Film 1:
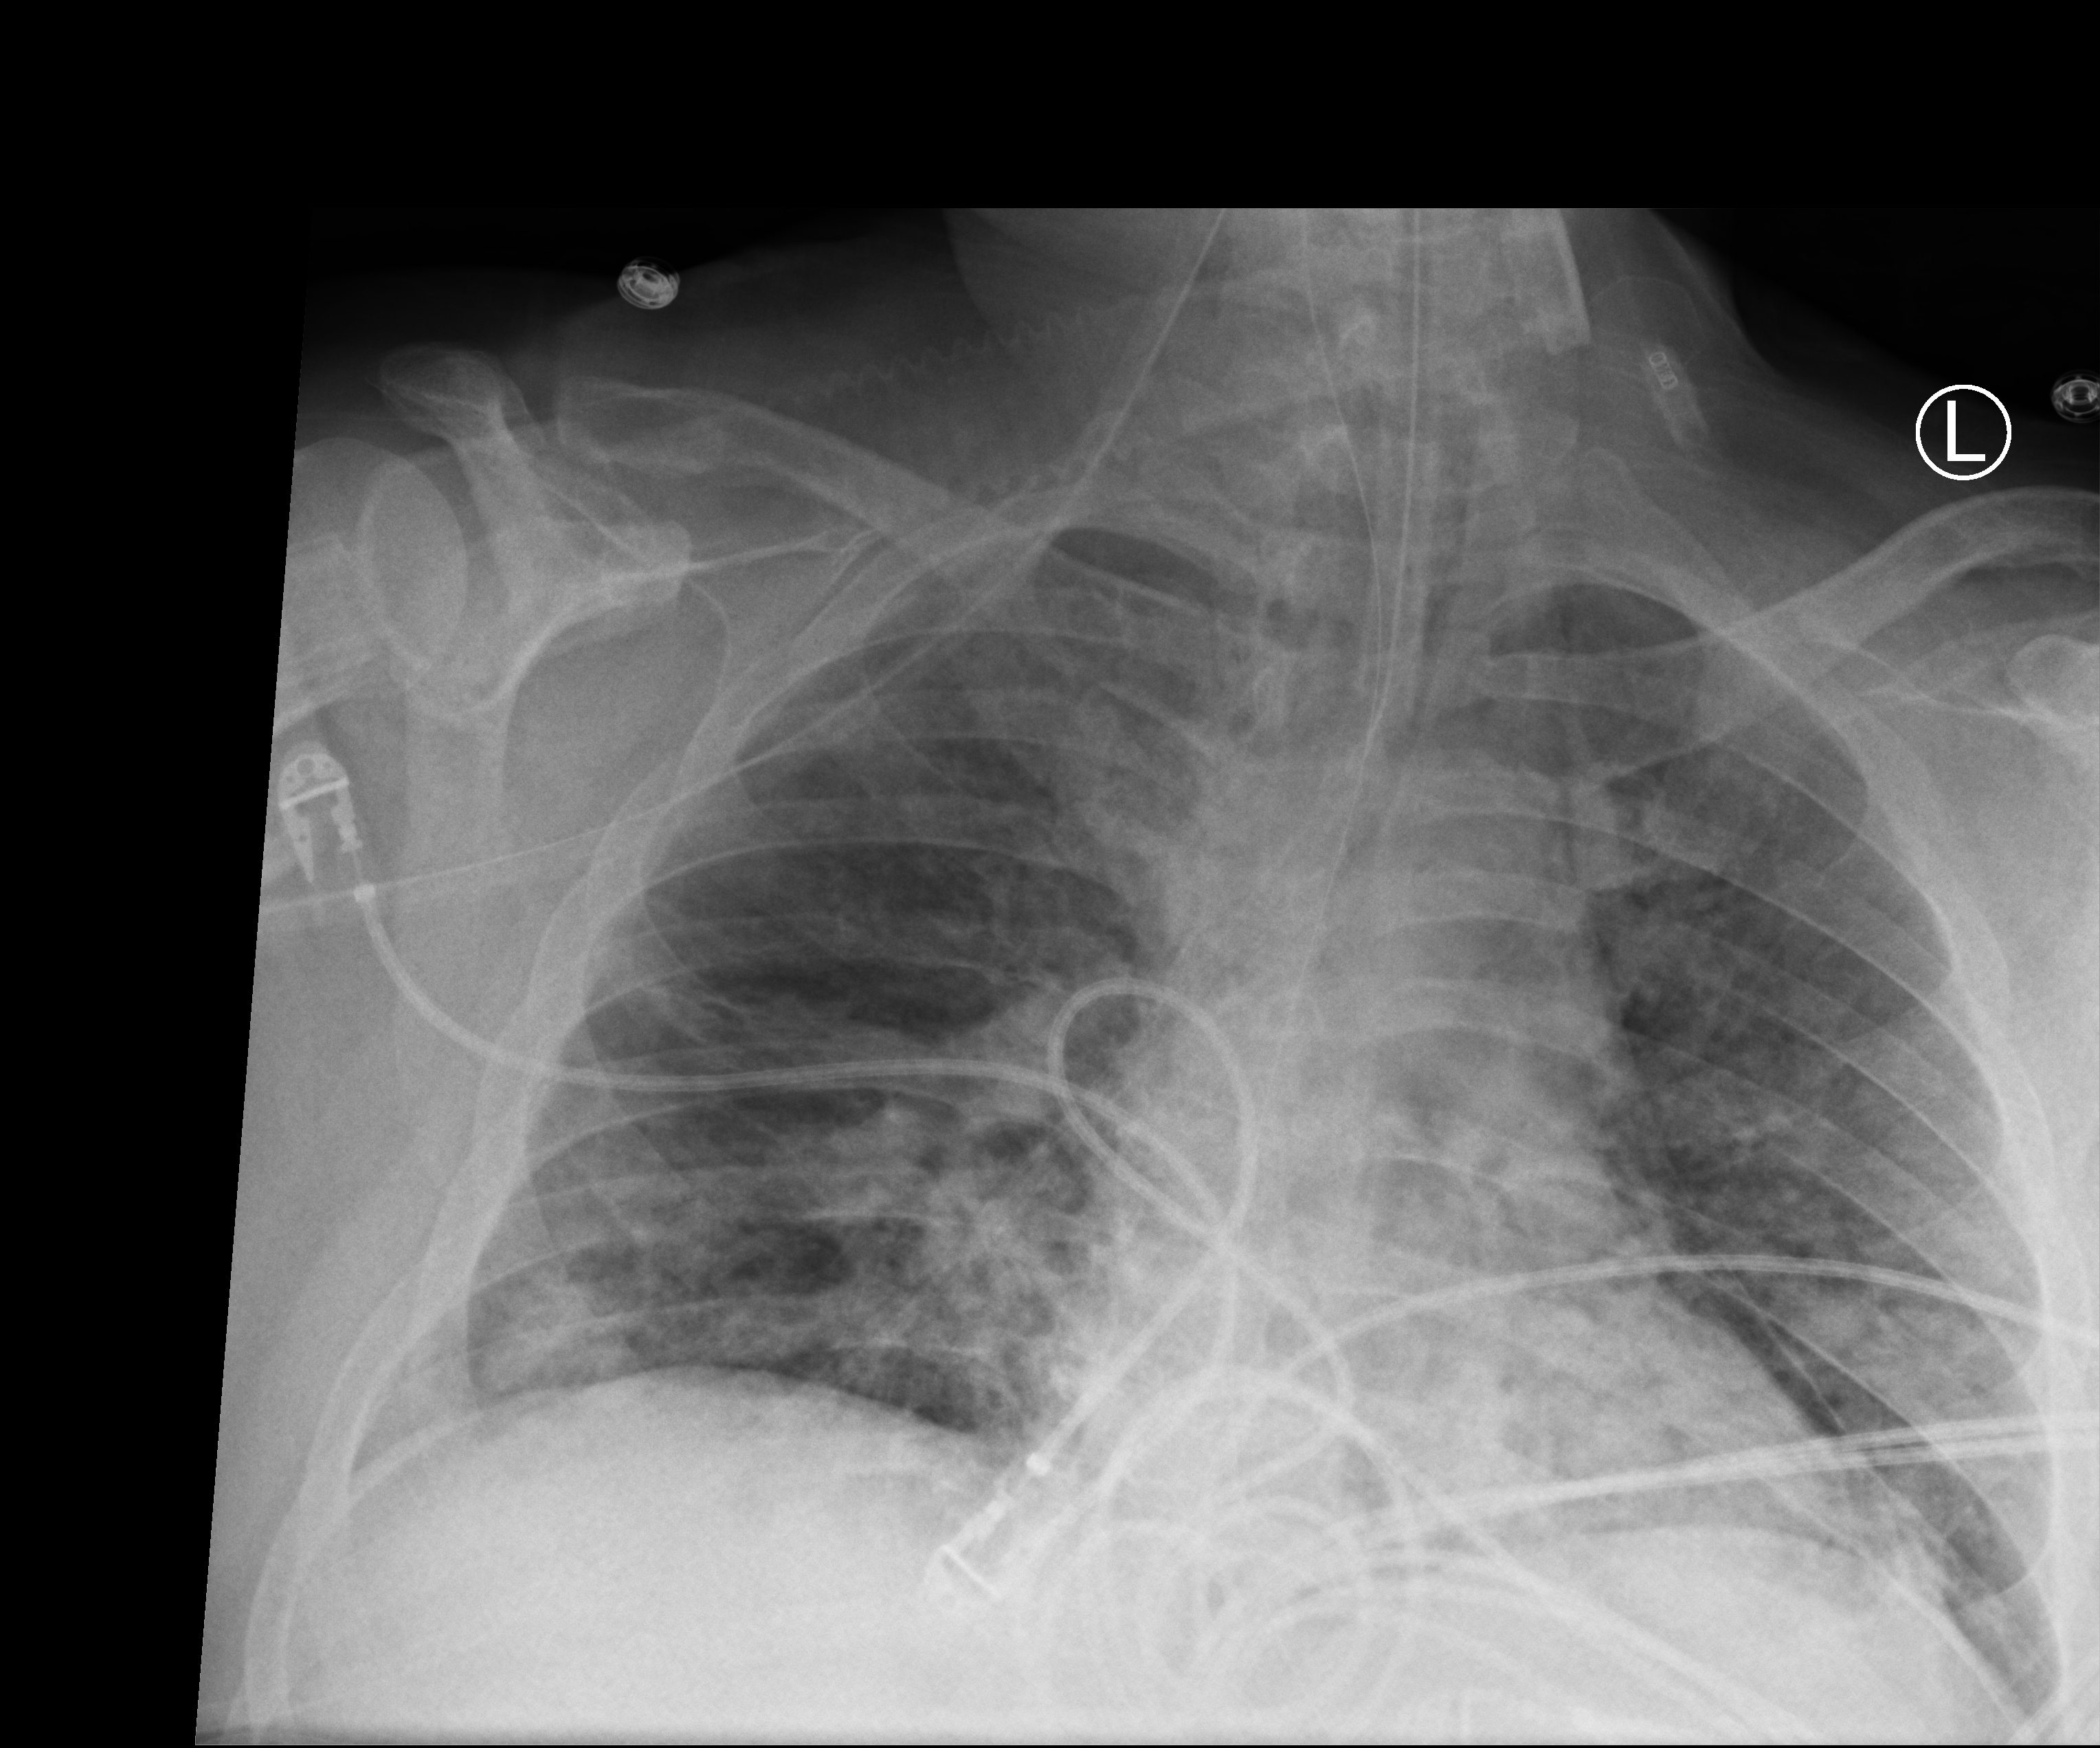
Frontal chest film.
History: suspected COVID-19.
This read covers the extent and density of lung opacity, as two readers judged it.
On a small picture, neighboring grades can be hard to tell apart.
Right lung: mixed opacity, mostly ground-glass, involving 51–100% (readers differ). Left lung: mixed opacity, mostly ground-glass, involving over 75%.
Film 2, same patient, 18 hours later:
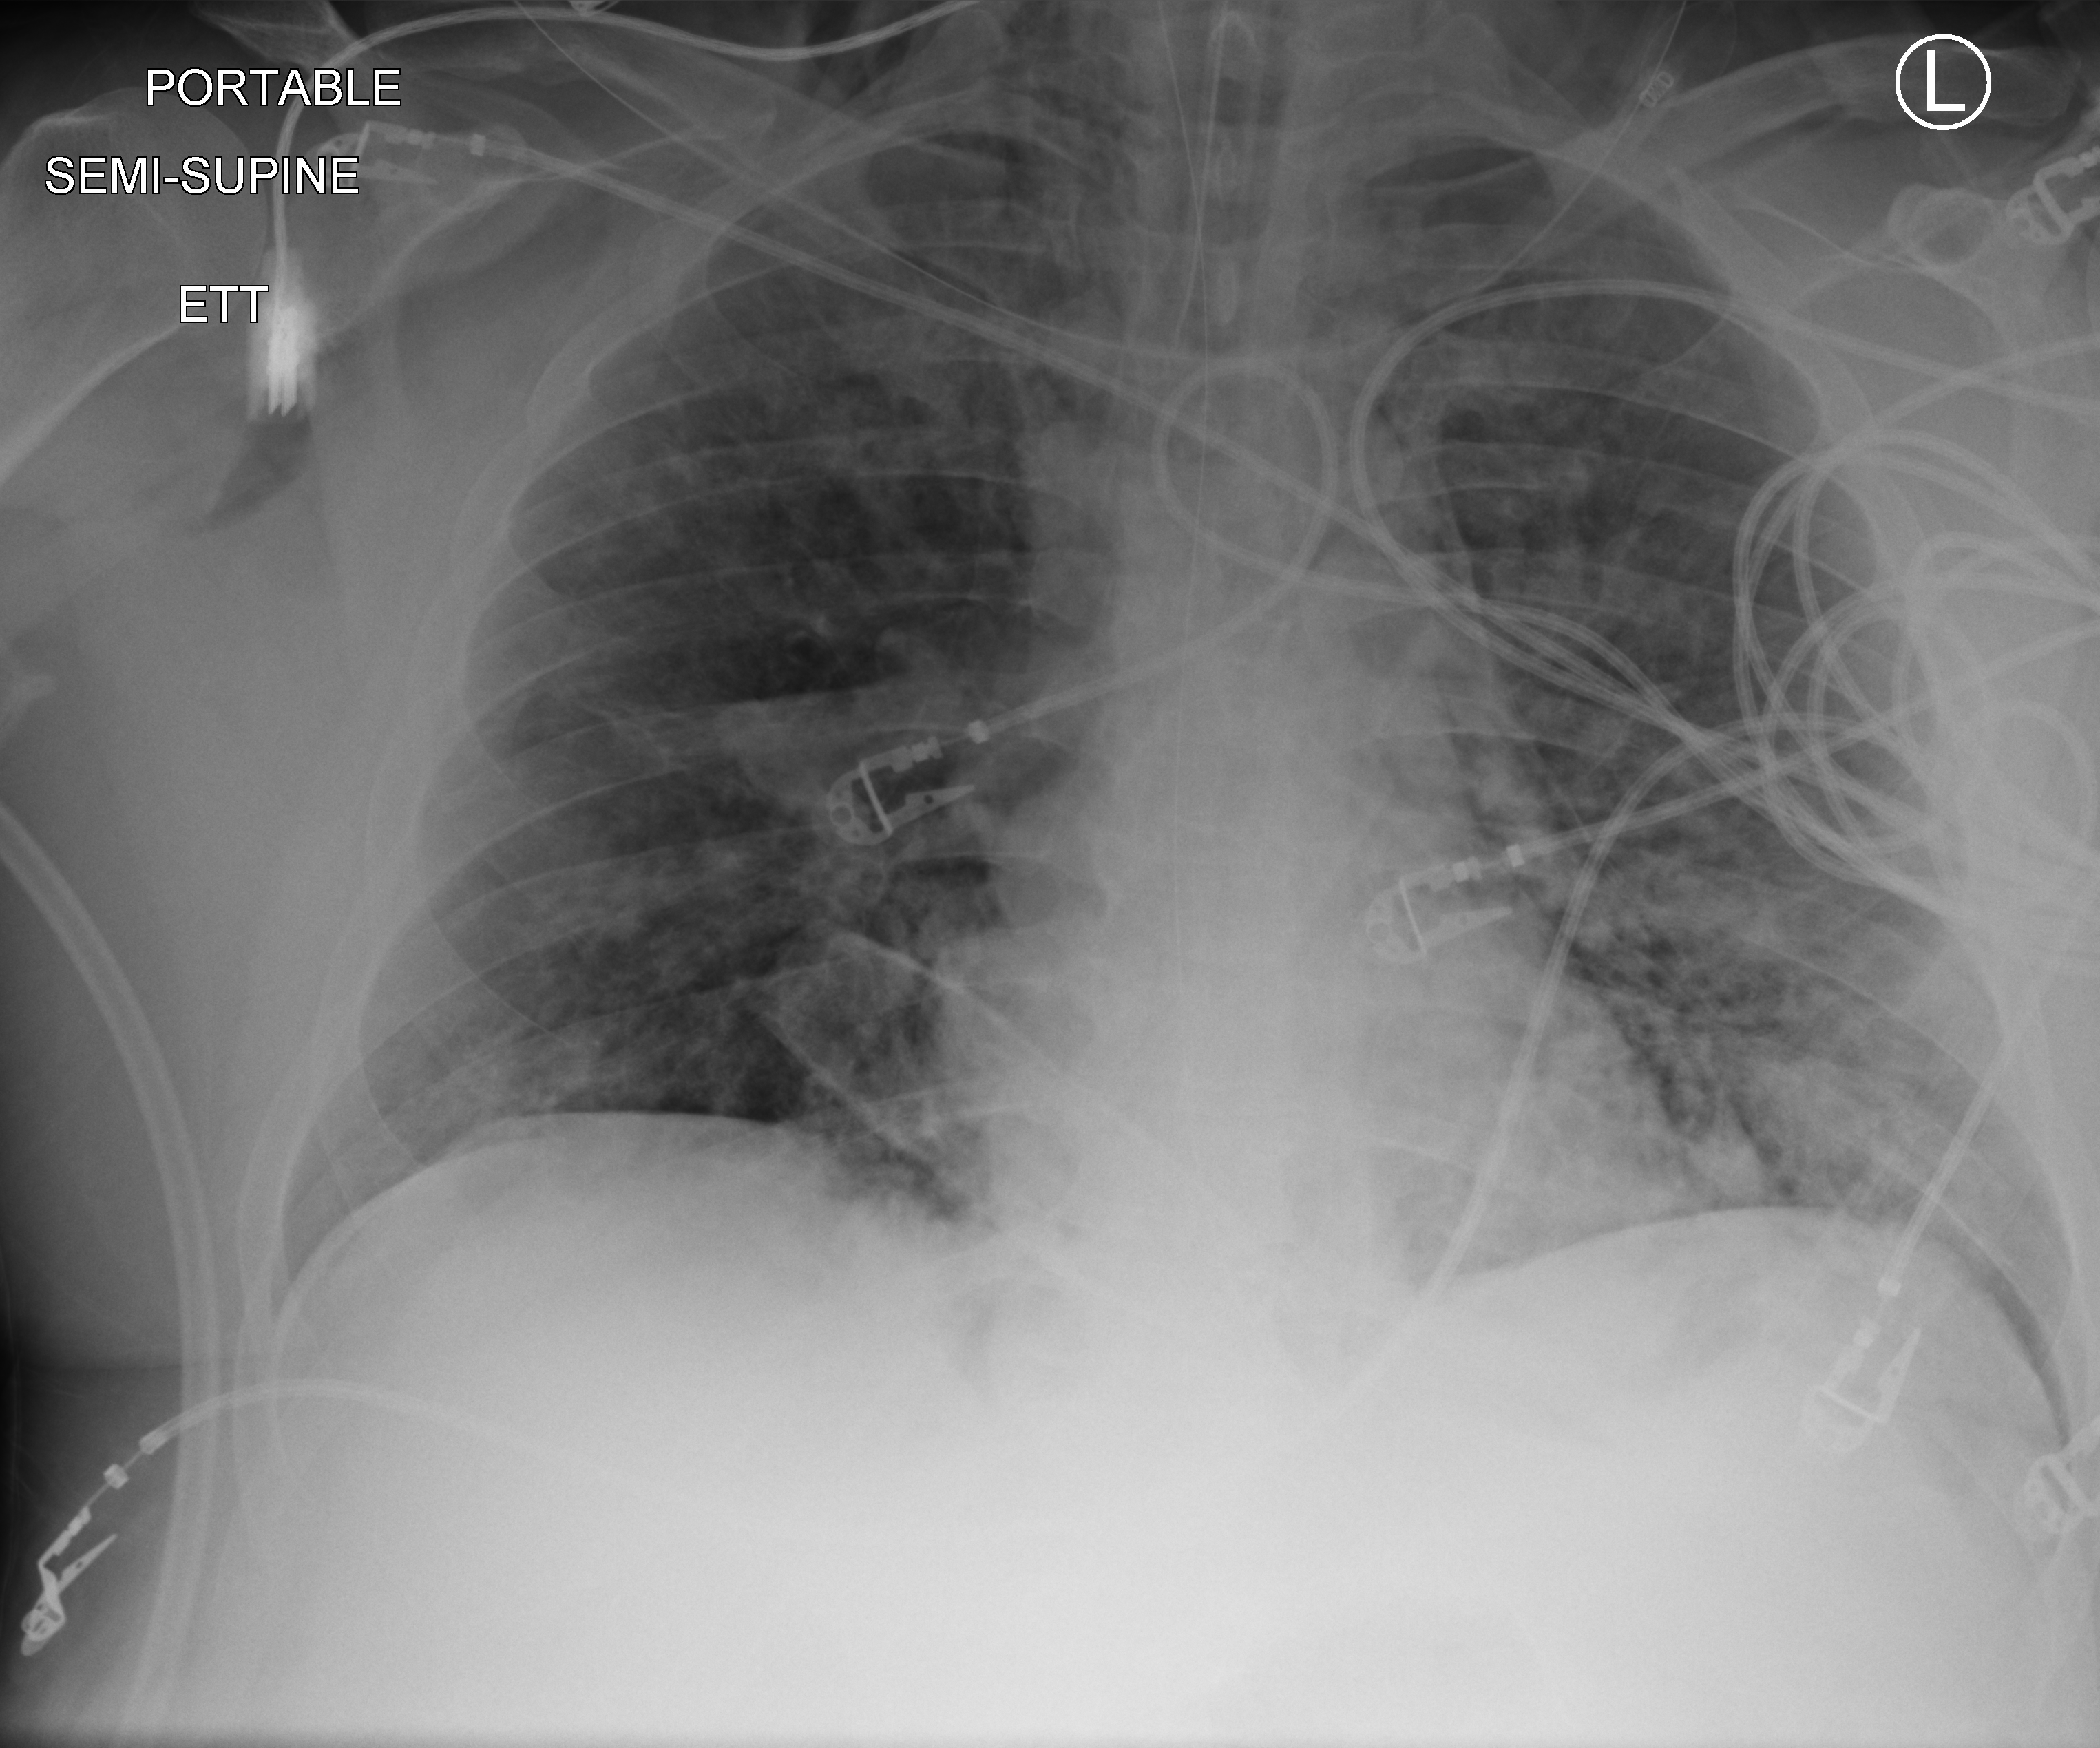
Right lung: mixed opacity, mostly ground-glass, involving over 75%. Left lung: mixed opacity, mostly ground-glass, involving over 75%.
Note: left pneumothorax.
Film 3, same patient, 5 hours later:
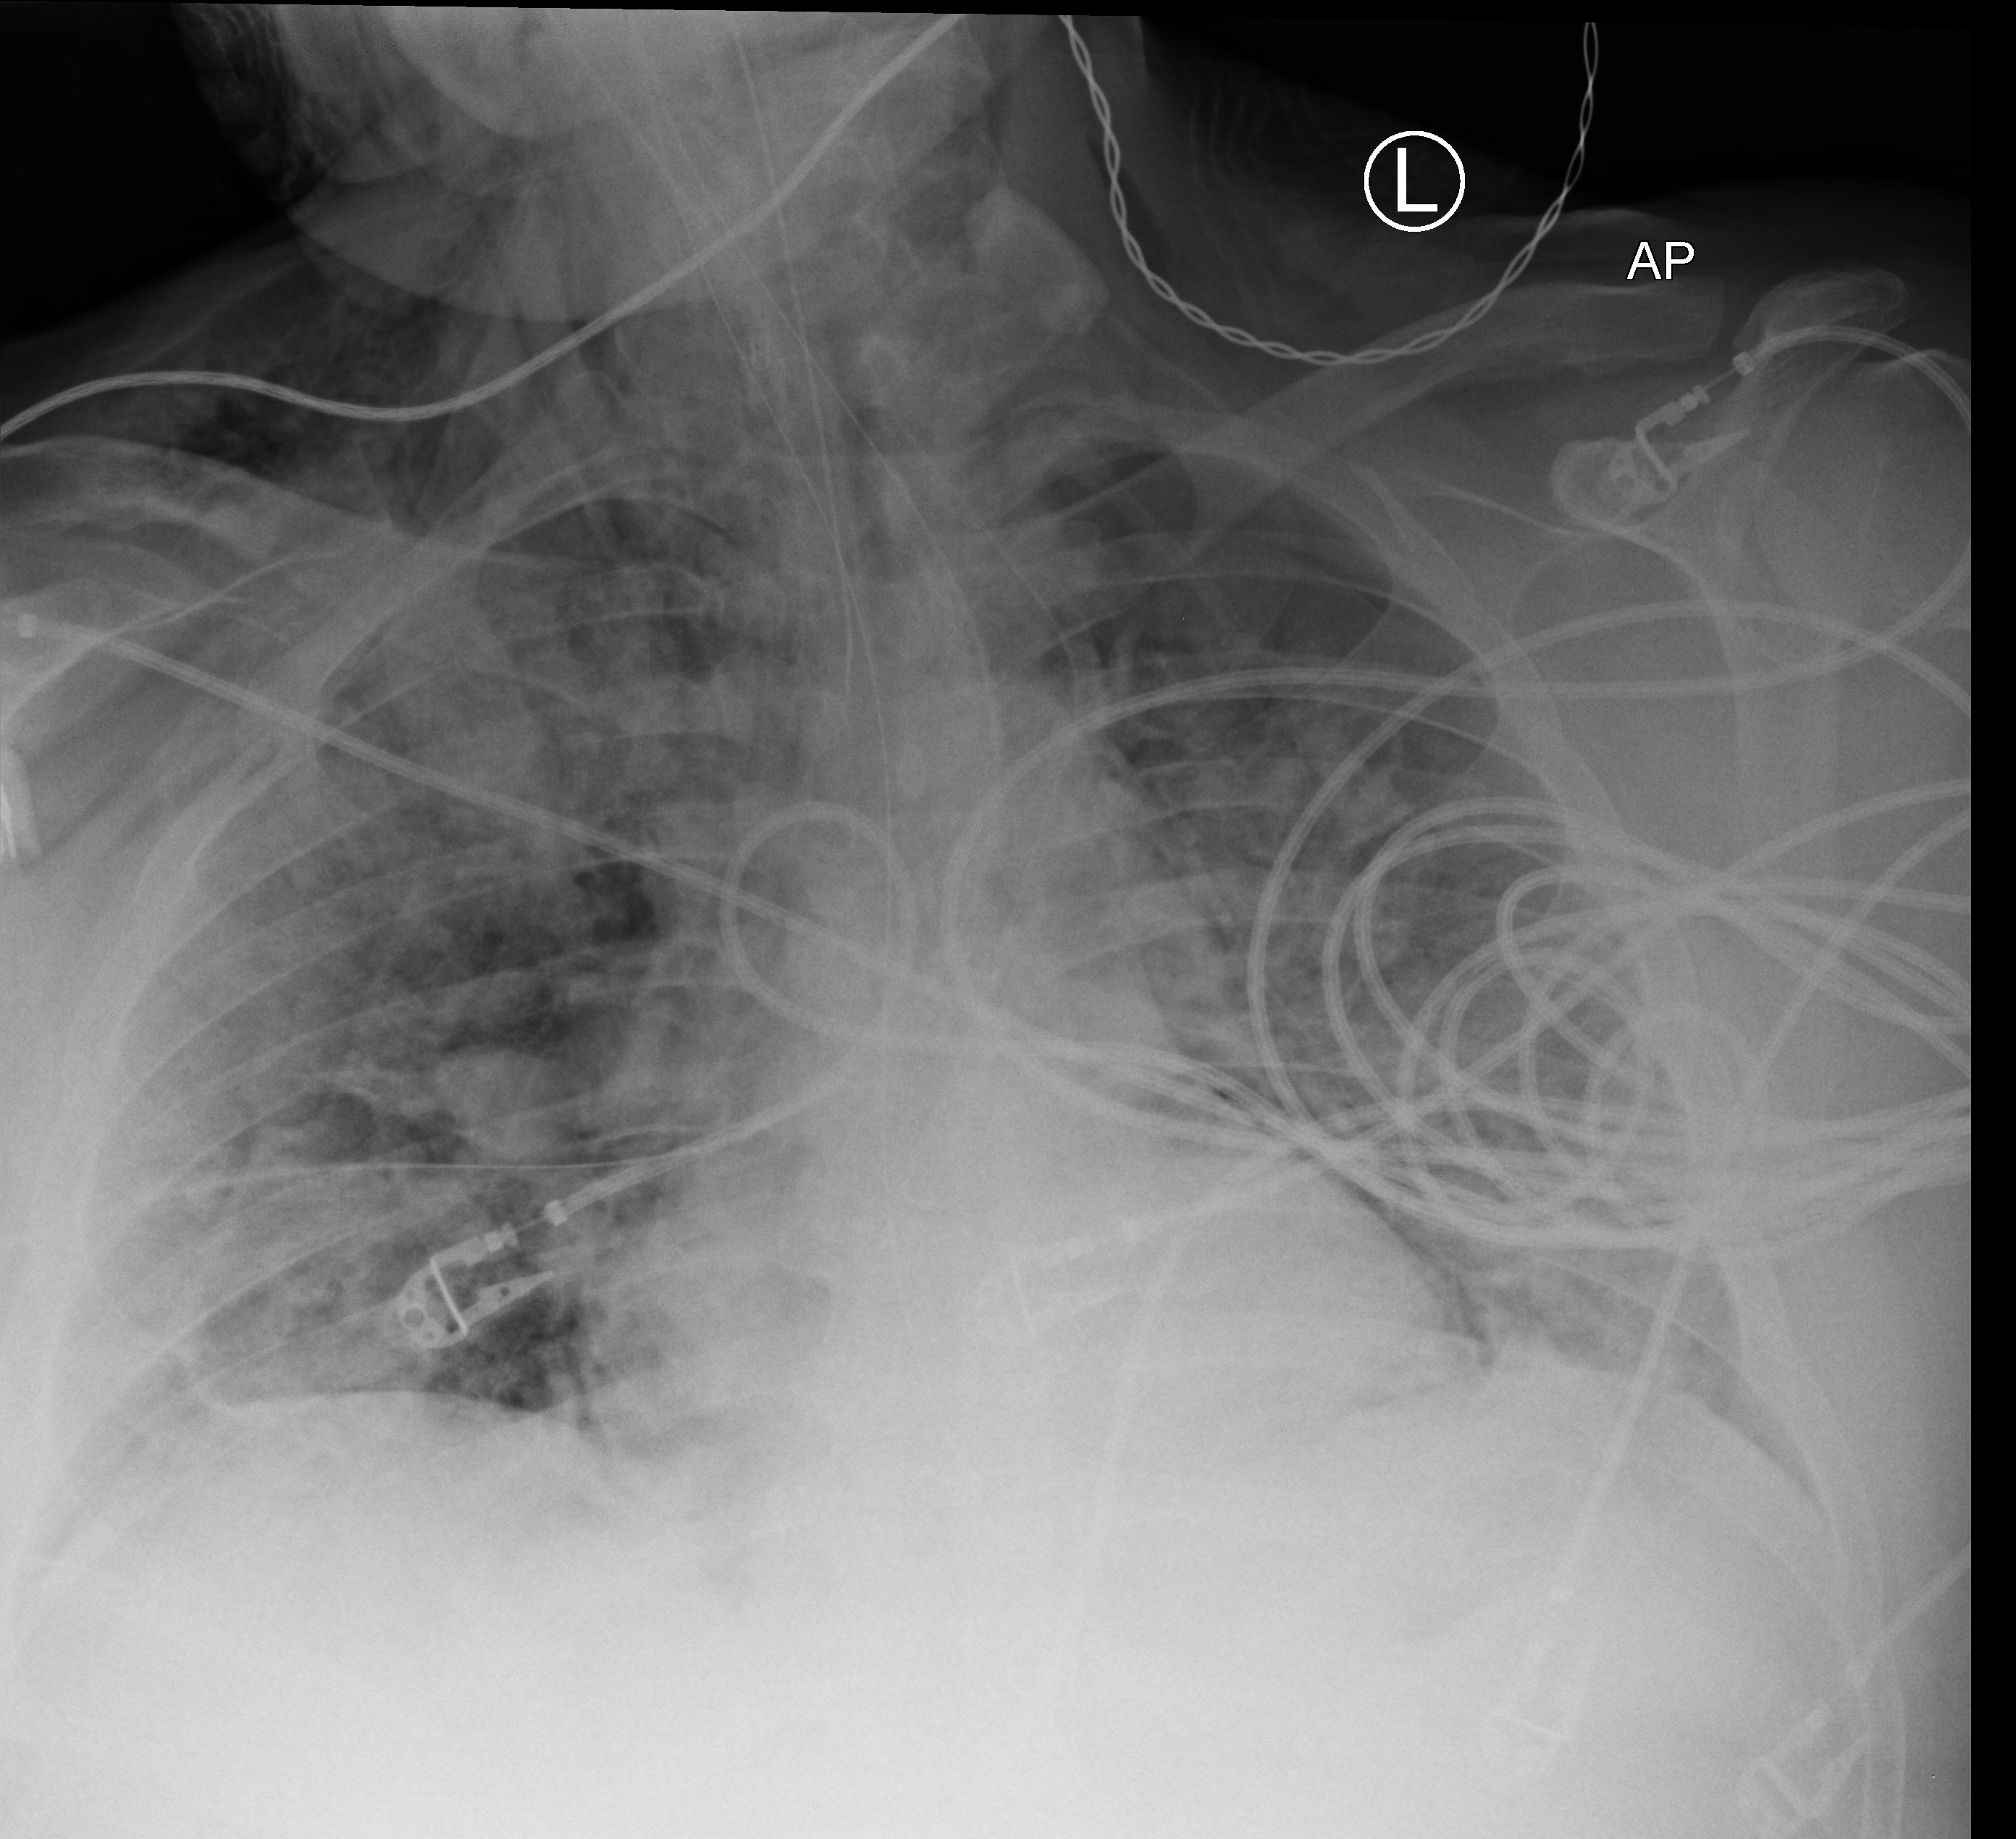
Right lung: mixed opacity, mostly ground-glass, involving over 75%. Left lung: mixed opacity, mostly ground-glass, involving over 75%.
Note: left pneumothorax.
Mean total extent rose from 7.5 of 8 on the first film to 8 on the last.